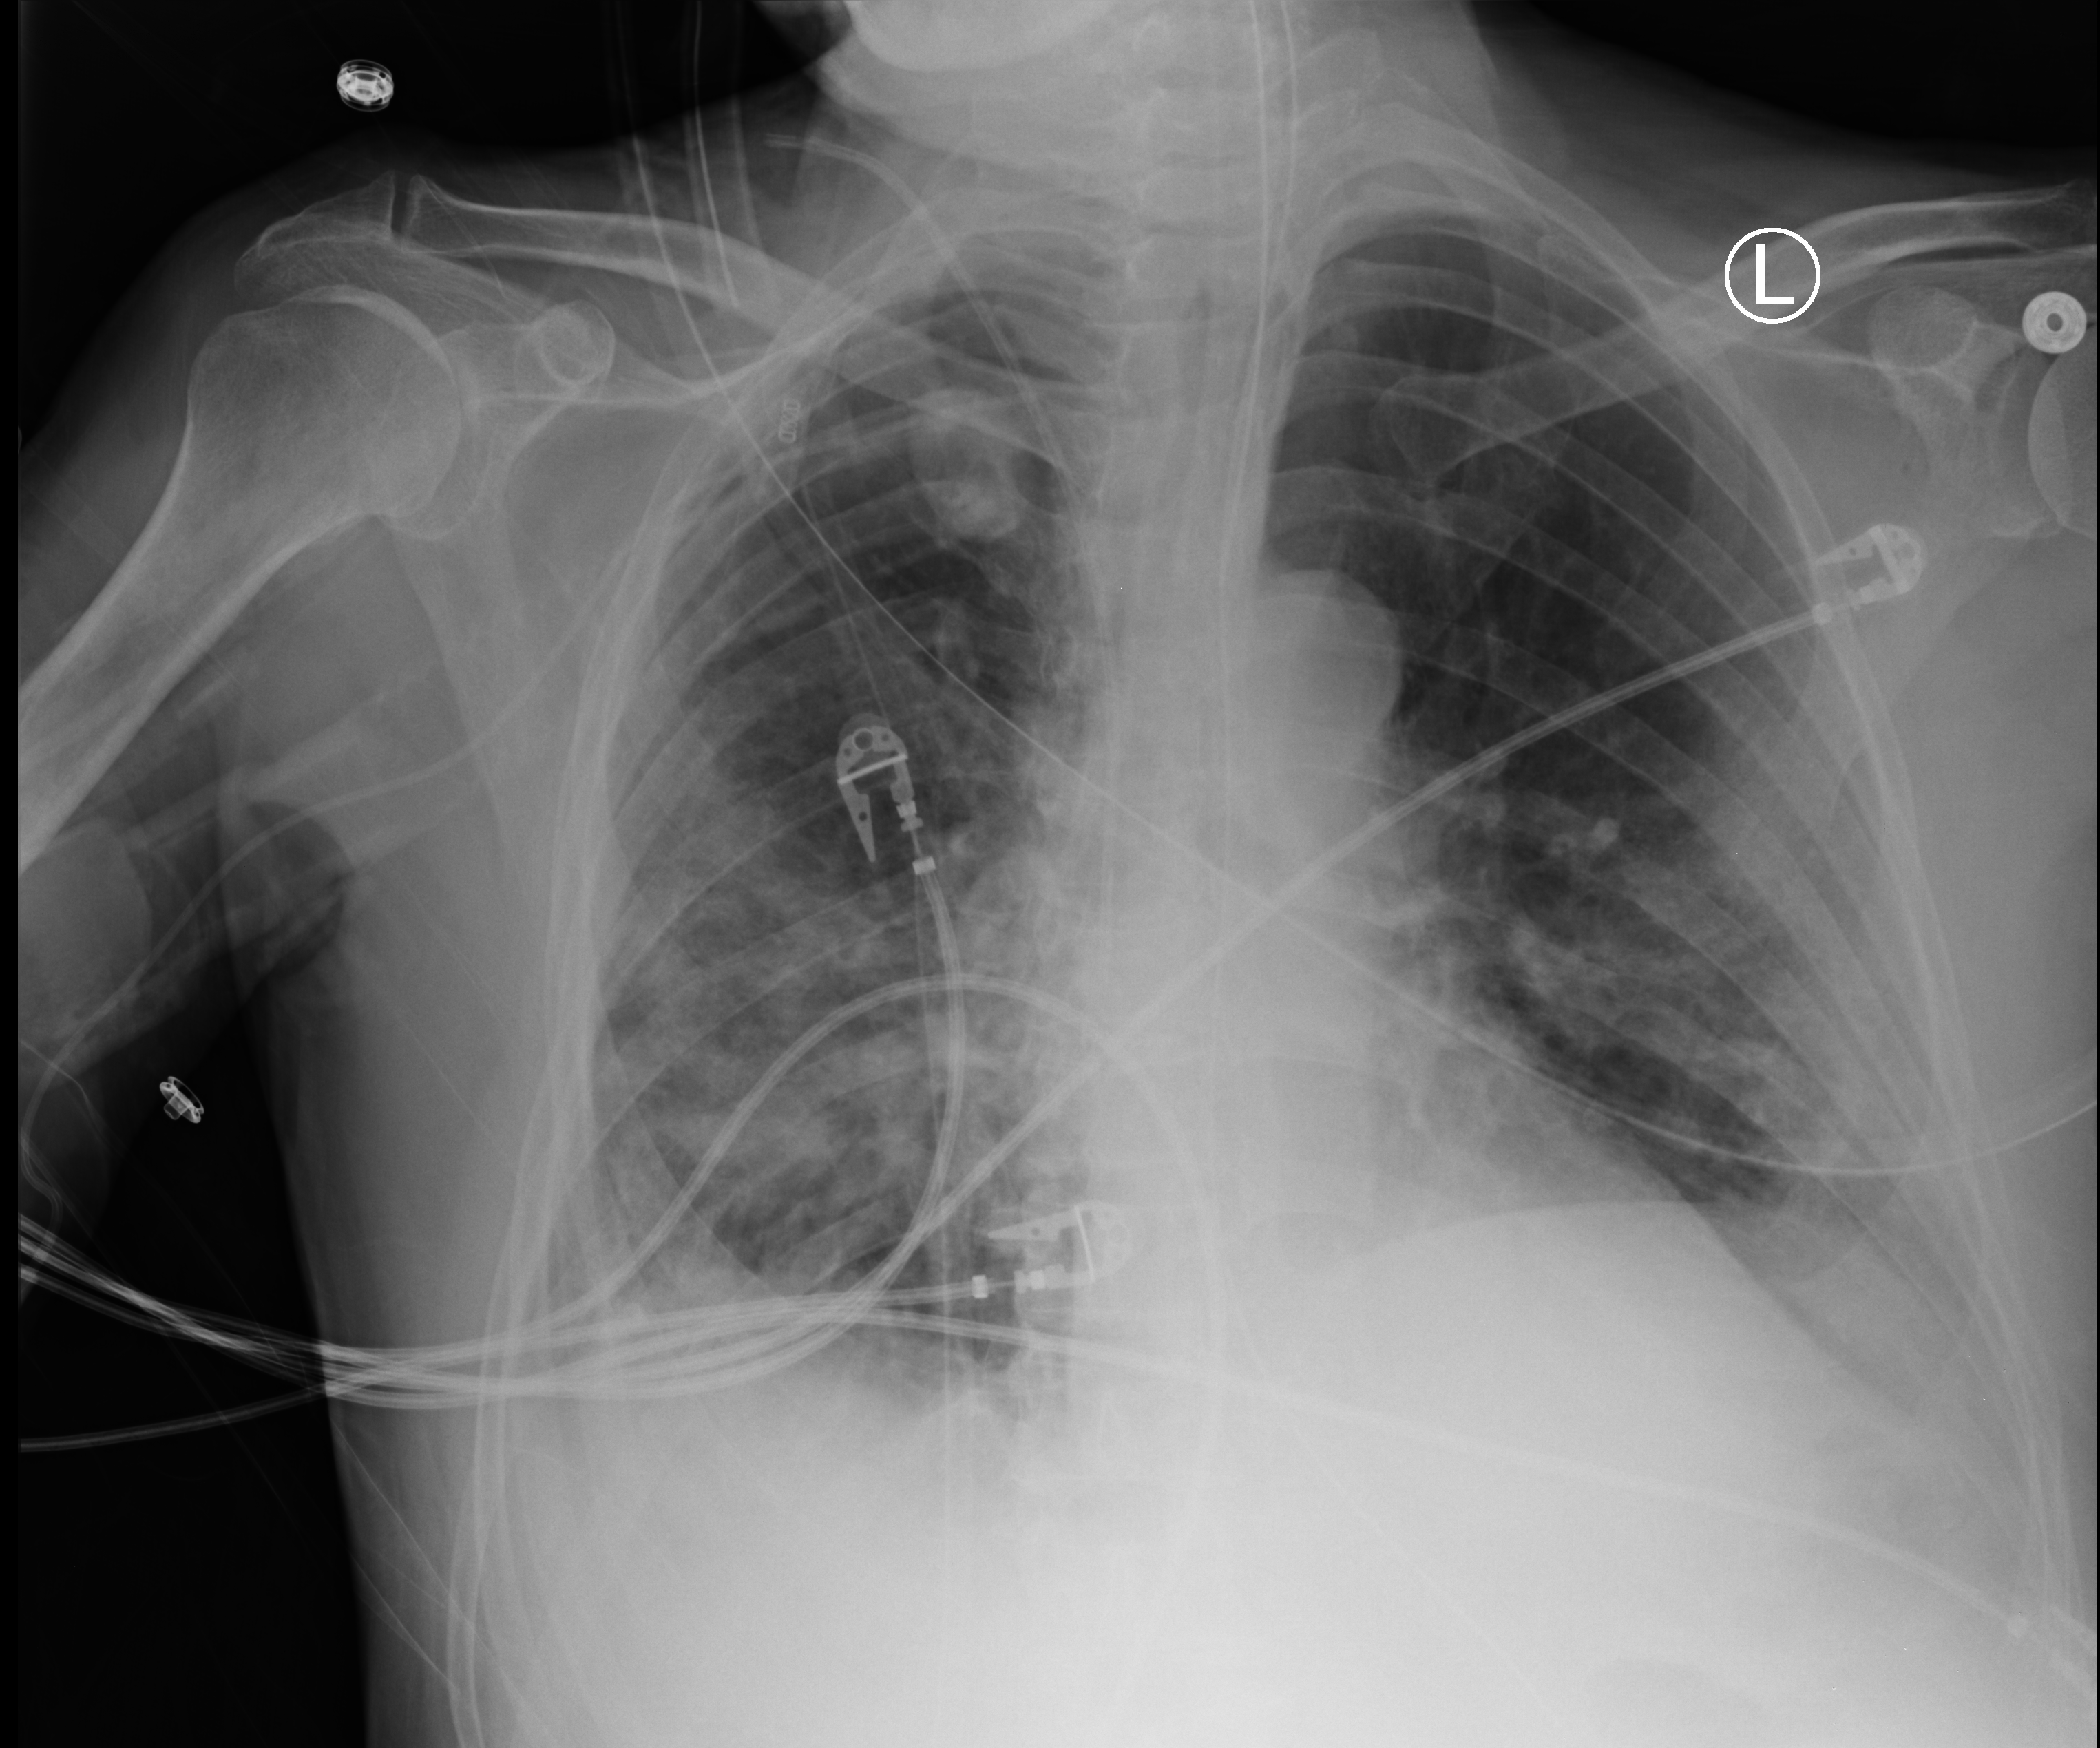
Chest X-ray, frontal view.
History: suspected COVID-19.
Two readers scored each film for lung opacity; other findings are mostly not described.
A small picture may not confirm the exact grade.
Right lung: mixed opacity, mostly ground-glass, involving 51–75%. Left lung: one reader saw ground-glass opacity, involving 25–50%; the other saw mixed opacity, mostly ground-glass, involving 25–50%.